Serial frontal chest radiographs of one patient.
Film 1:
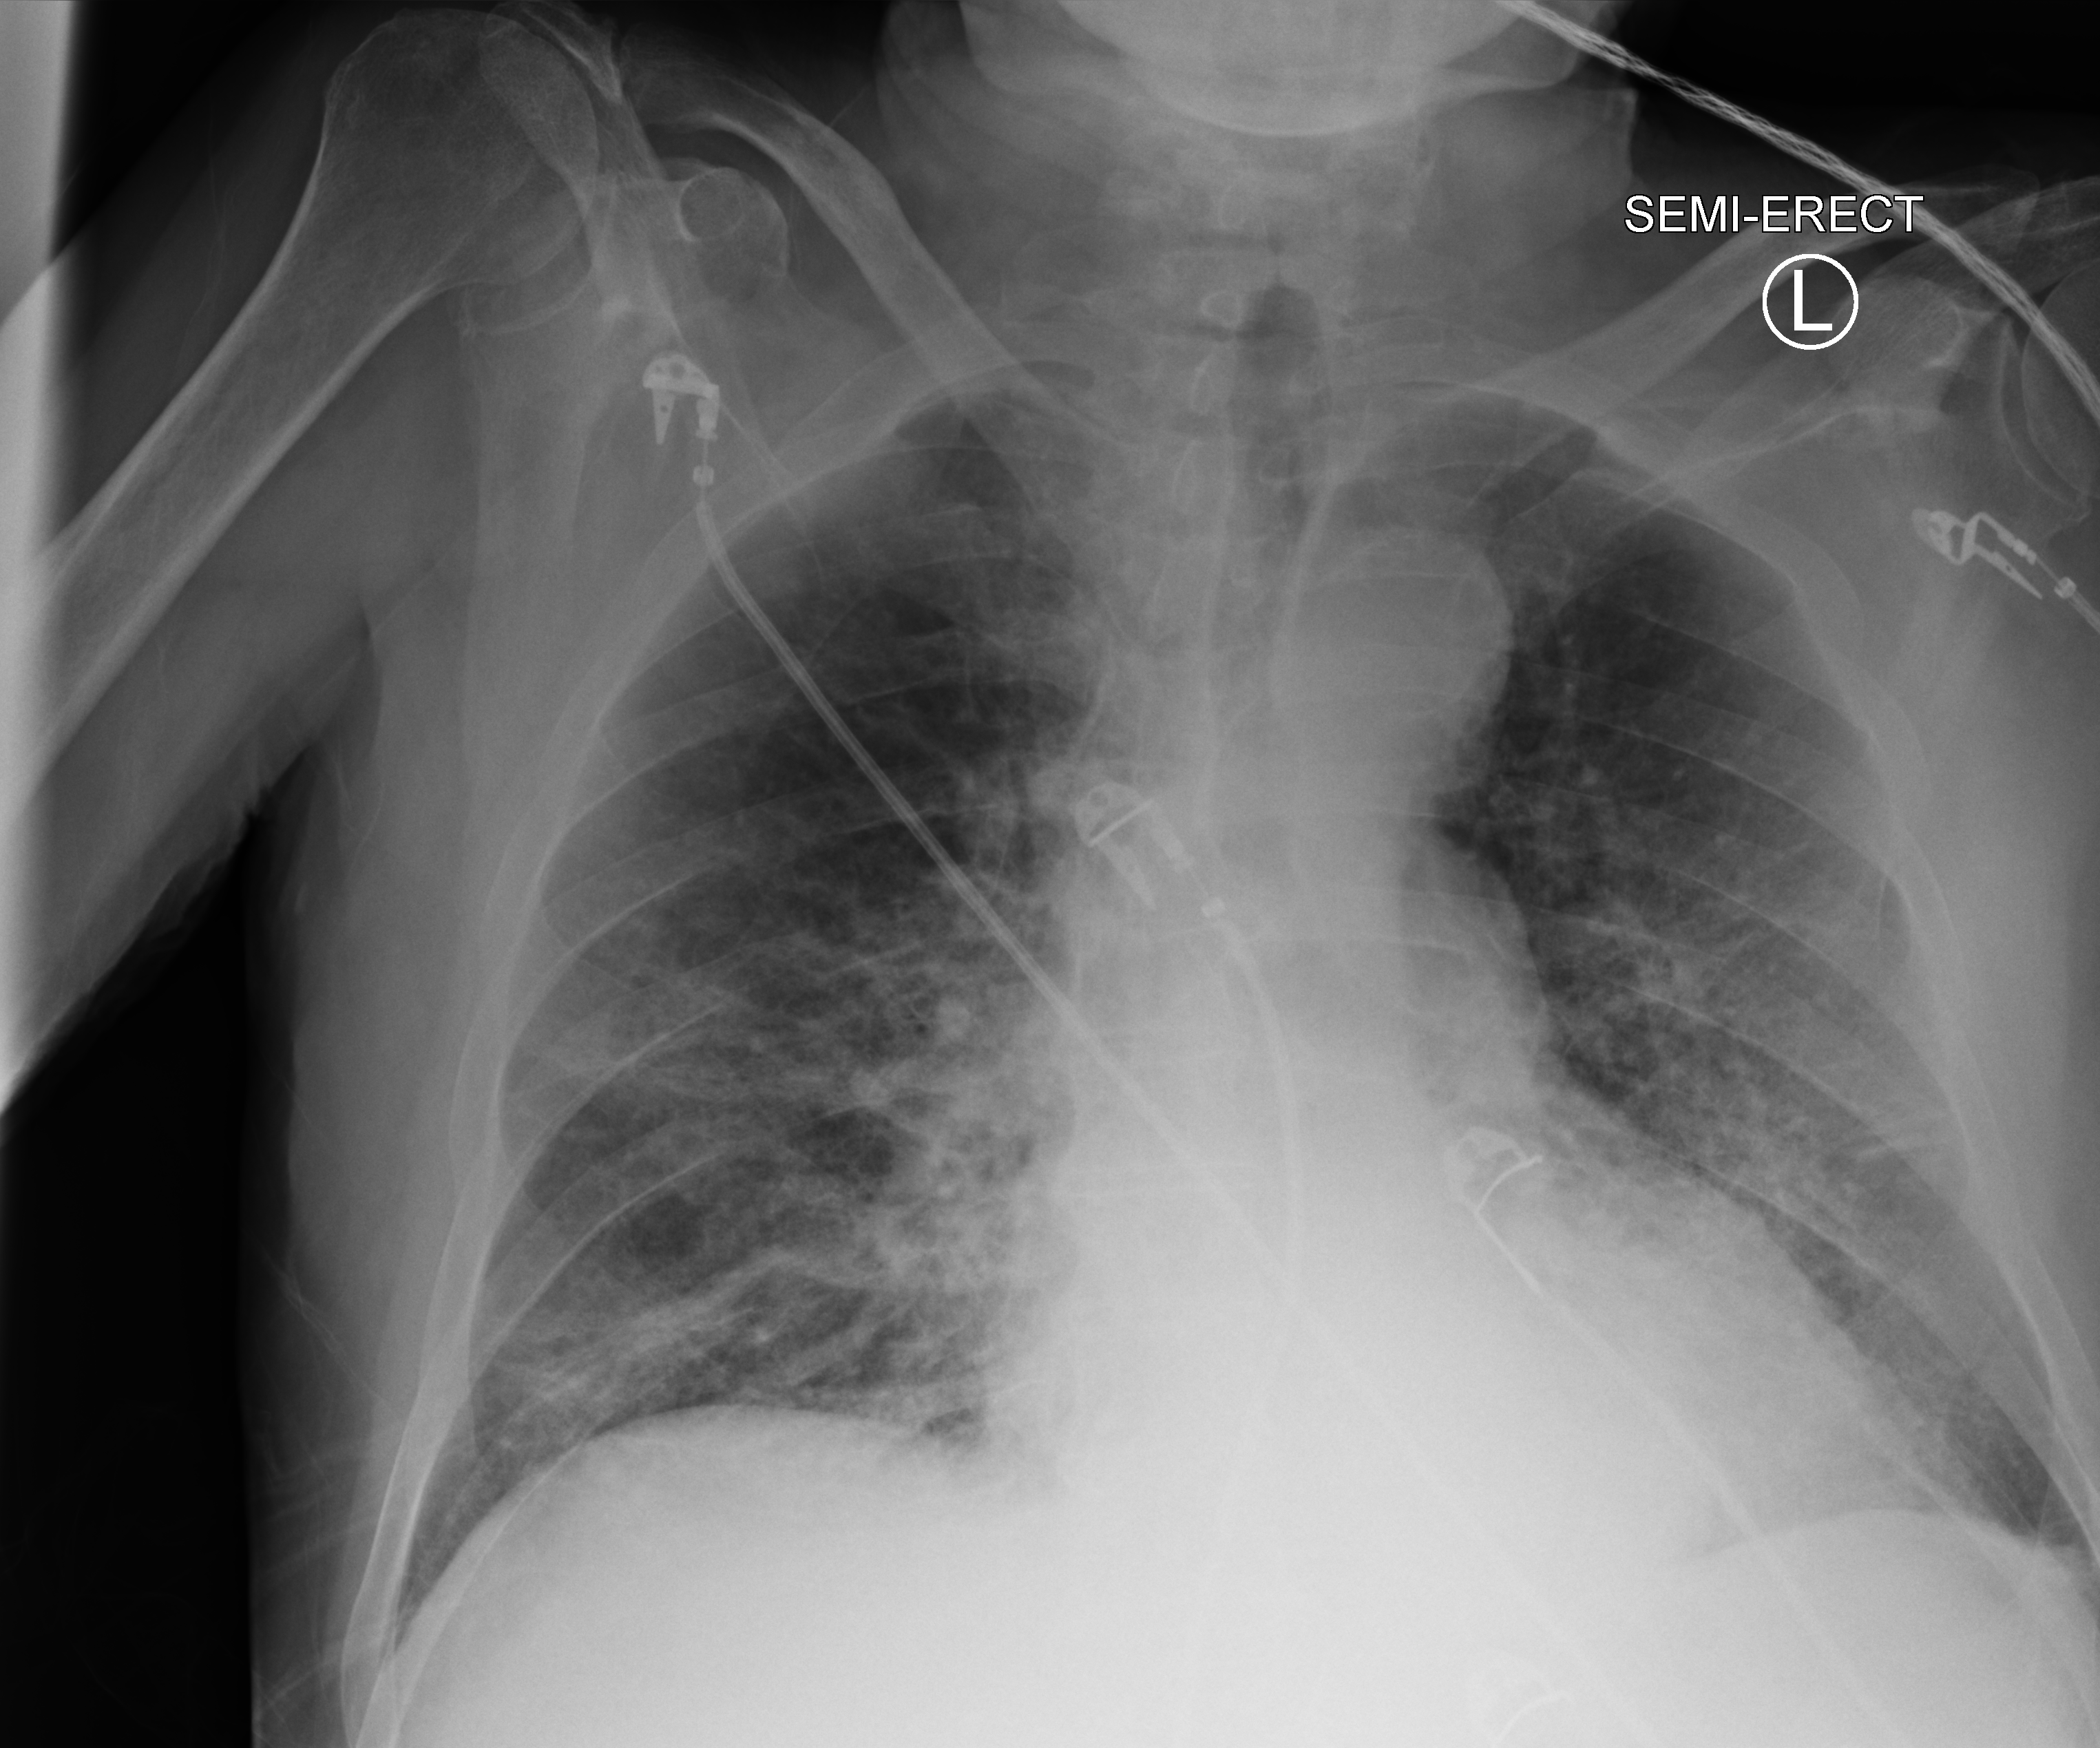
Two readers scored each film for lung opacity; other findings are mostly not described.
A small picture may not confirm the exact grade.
Right lung: ground-glass opacity, involving 25–50%. Left lung: one reader saw mixed opacity, mostly ground-glass, involving 25–50%; the other saw ground-glass opacity, involving 25–50%.
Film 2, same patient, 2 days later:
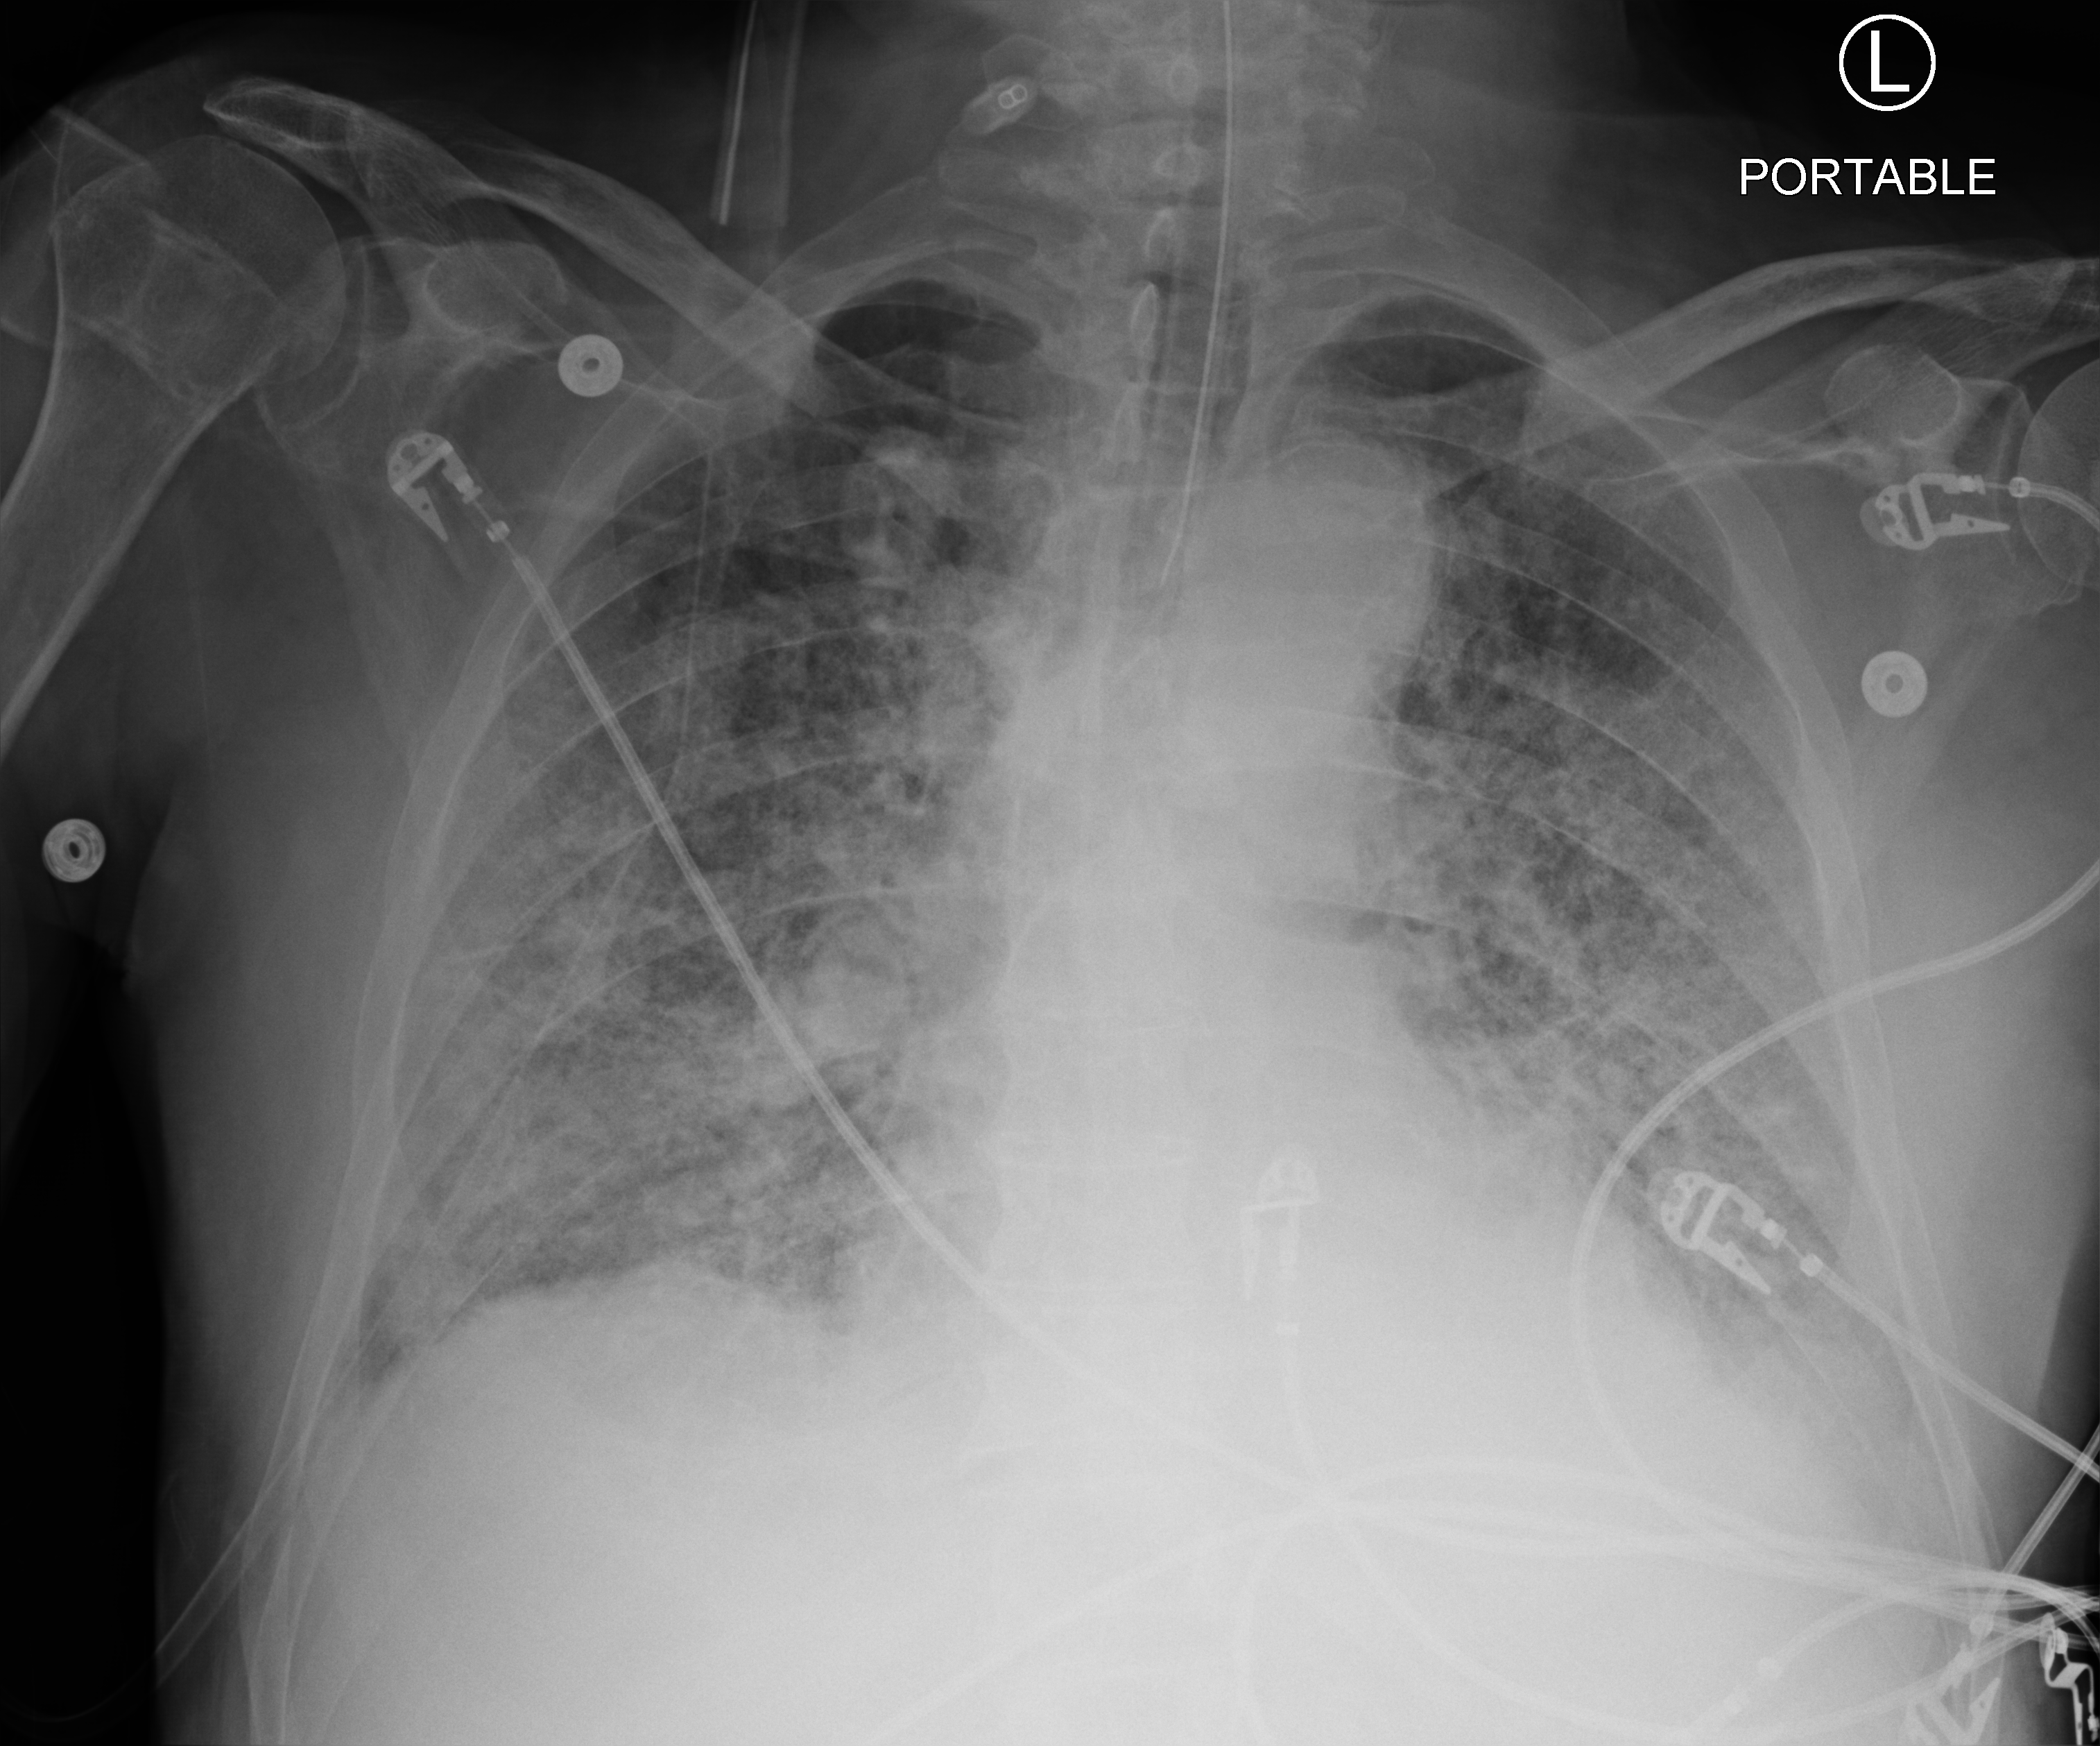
Right lung: ground-glass opacity, involving 51–100% (readers differ). Left lung: mixed opacity, mostly ground-glass, involving 51–100% (readers differ).
From the first film to the last, mean total extent rose from 4 to 7 of 8.